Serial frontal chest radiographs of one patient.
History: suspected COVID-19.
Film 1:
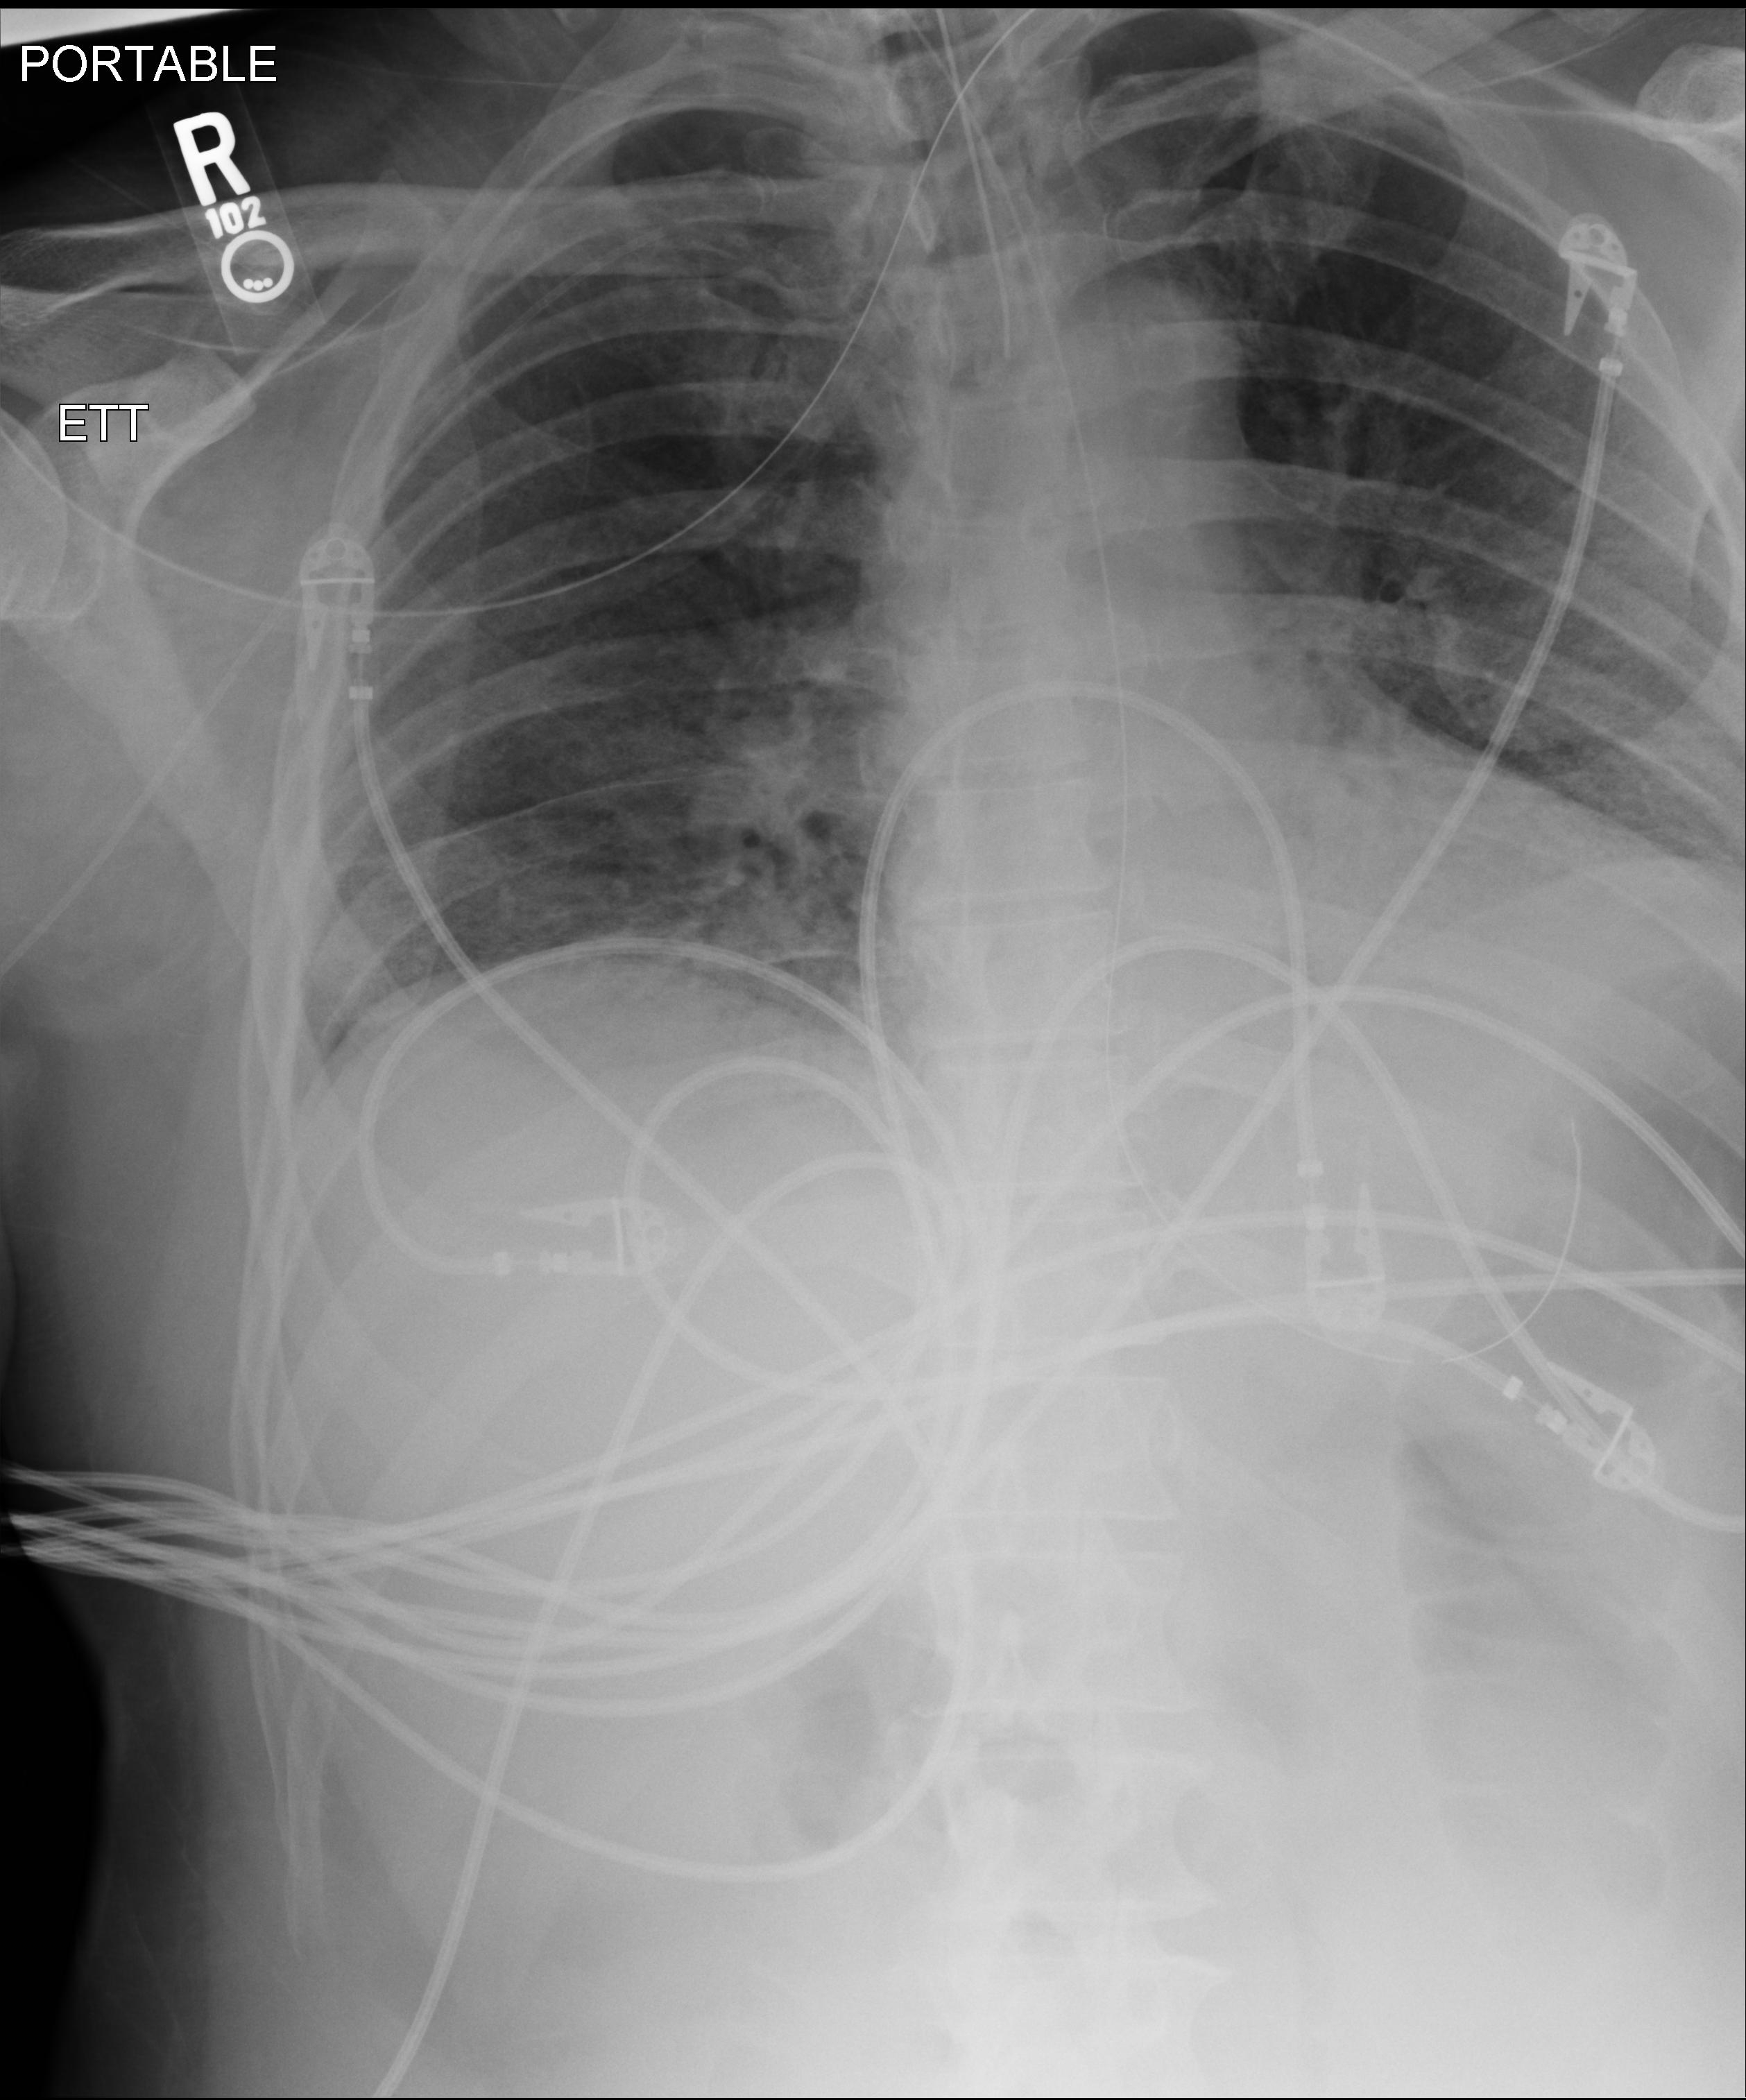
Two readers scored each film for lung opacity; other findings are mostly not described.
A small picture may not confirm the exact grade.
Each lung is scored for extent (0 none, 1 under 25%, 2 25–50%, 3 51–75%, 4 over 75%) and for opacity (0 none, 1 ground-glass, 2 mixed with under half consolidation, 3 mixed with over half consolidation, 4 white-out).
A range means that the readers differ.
Right lung extent 1–2, opacity 1; left lung extent 1–2, opacity 1. Mean totals: extent 3 of 8, opacity 2 of 8.
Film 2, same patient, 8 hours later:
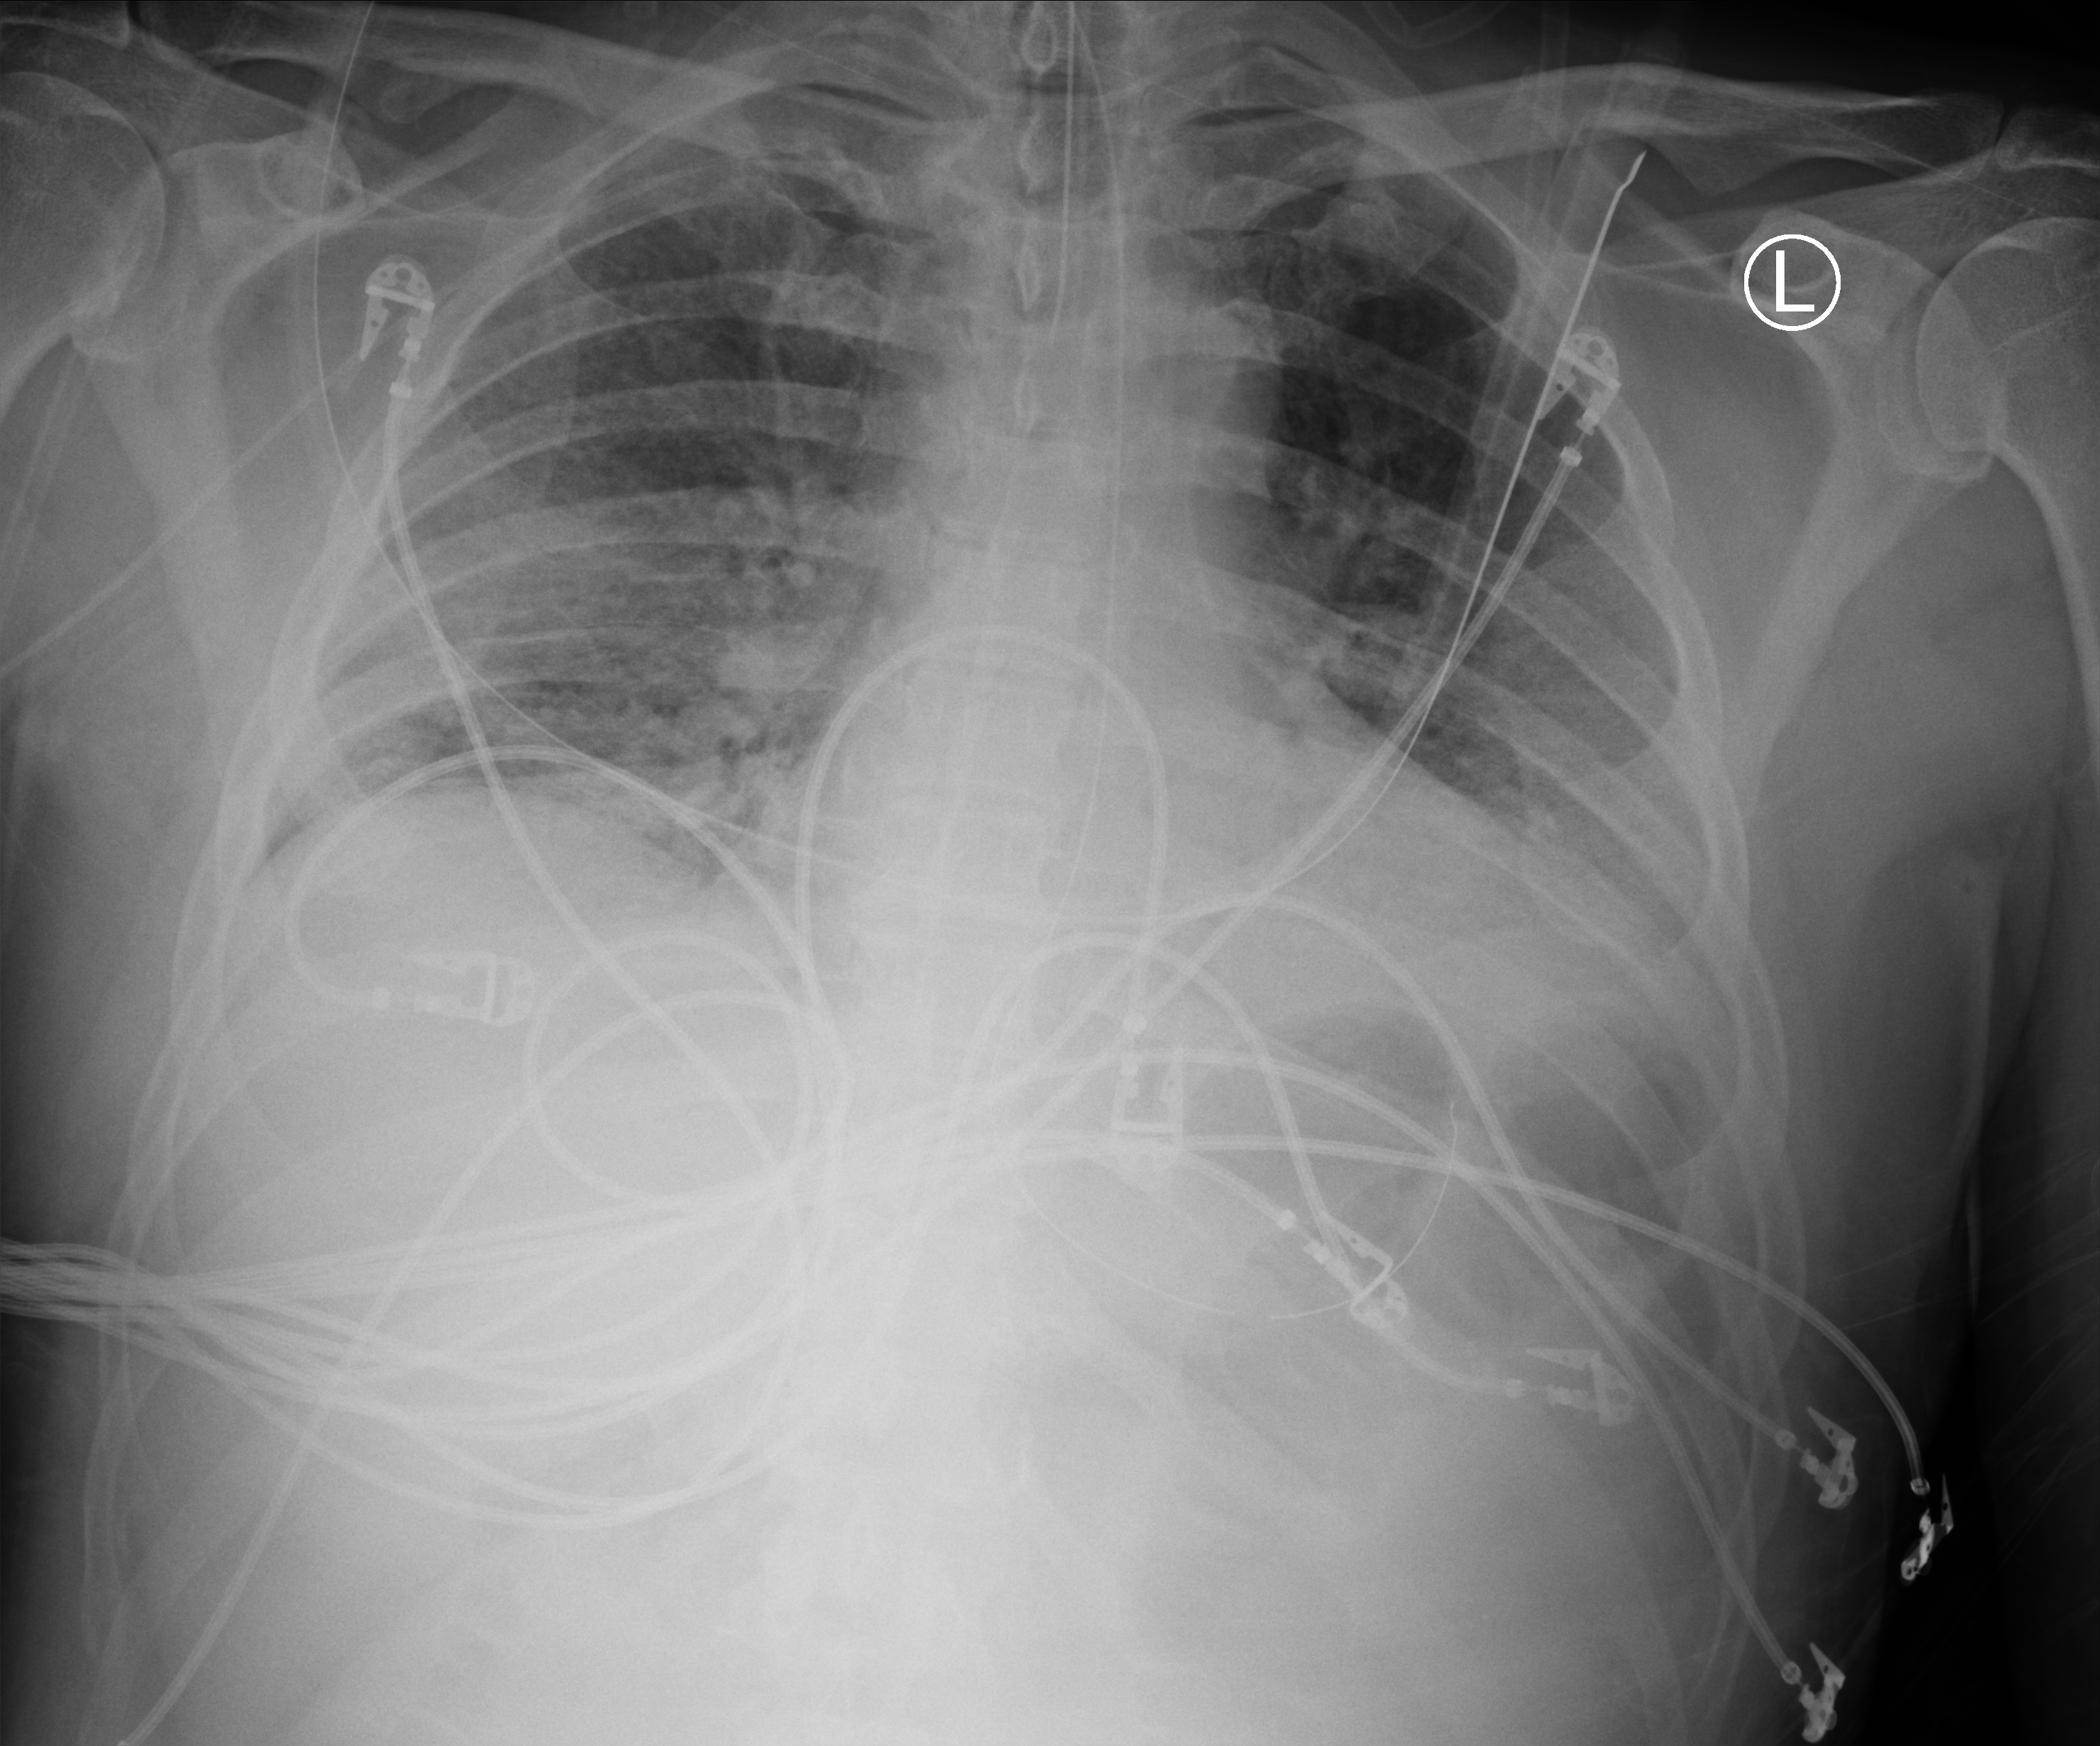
Right lung extent 2–3, opacity 1–2; left lung extent 2, opacity 1. Mean totals: extent 4.5 of 8, opacity 2.5 of 8.
Mean total extent rose from 3 of 8 on the first film to 4.5 on the last.